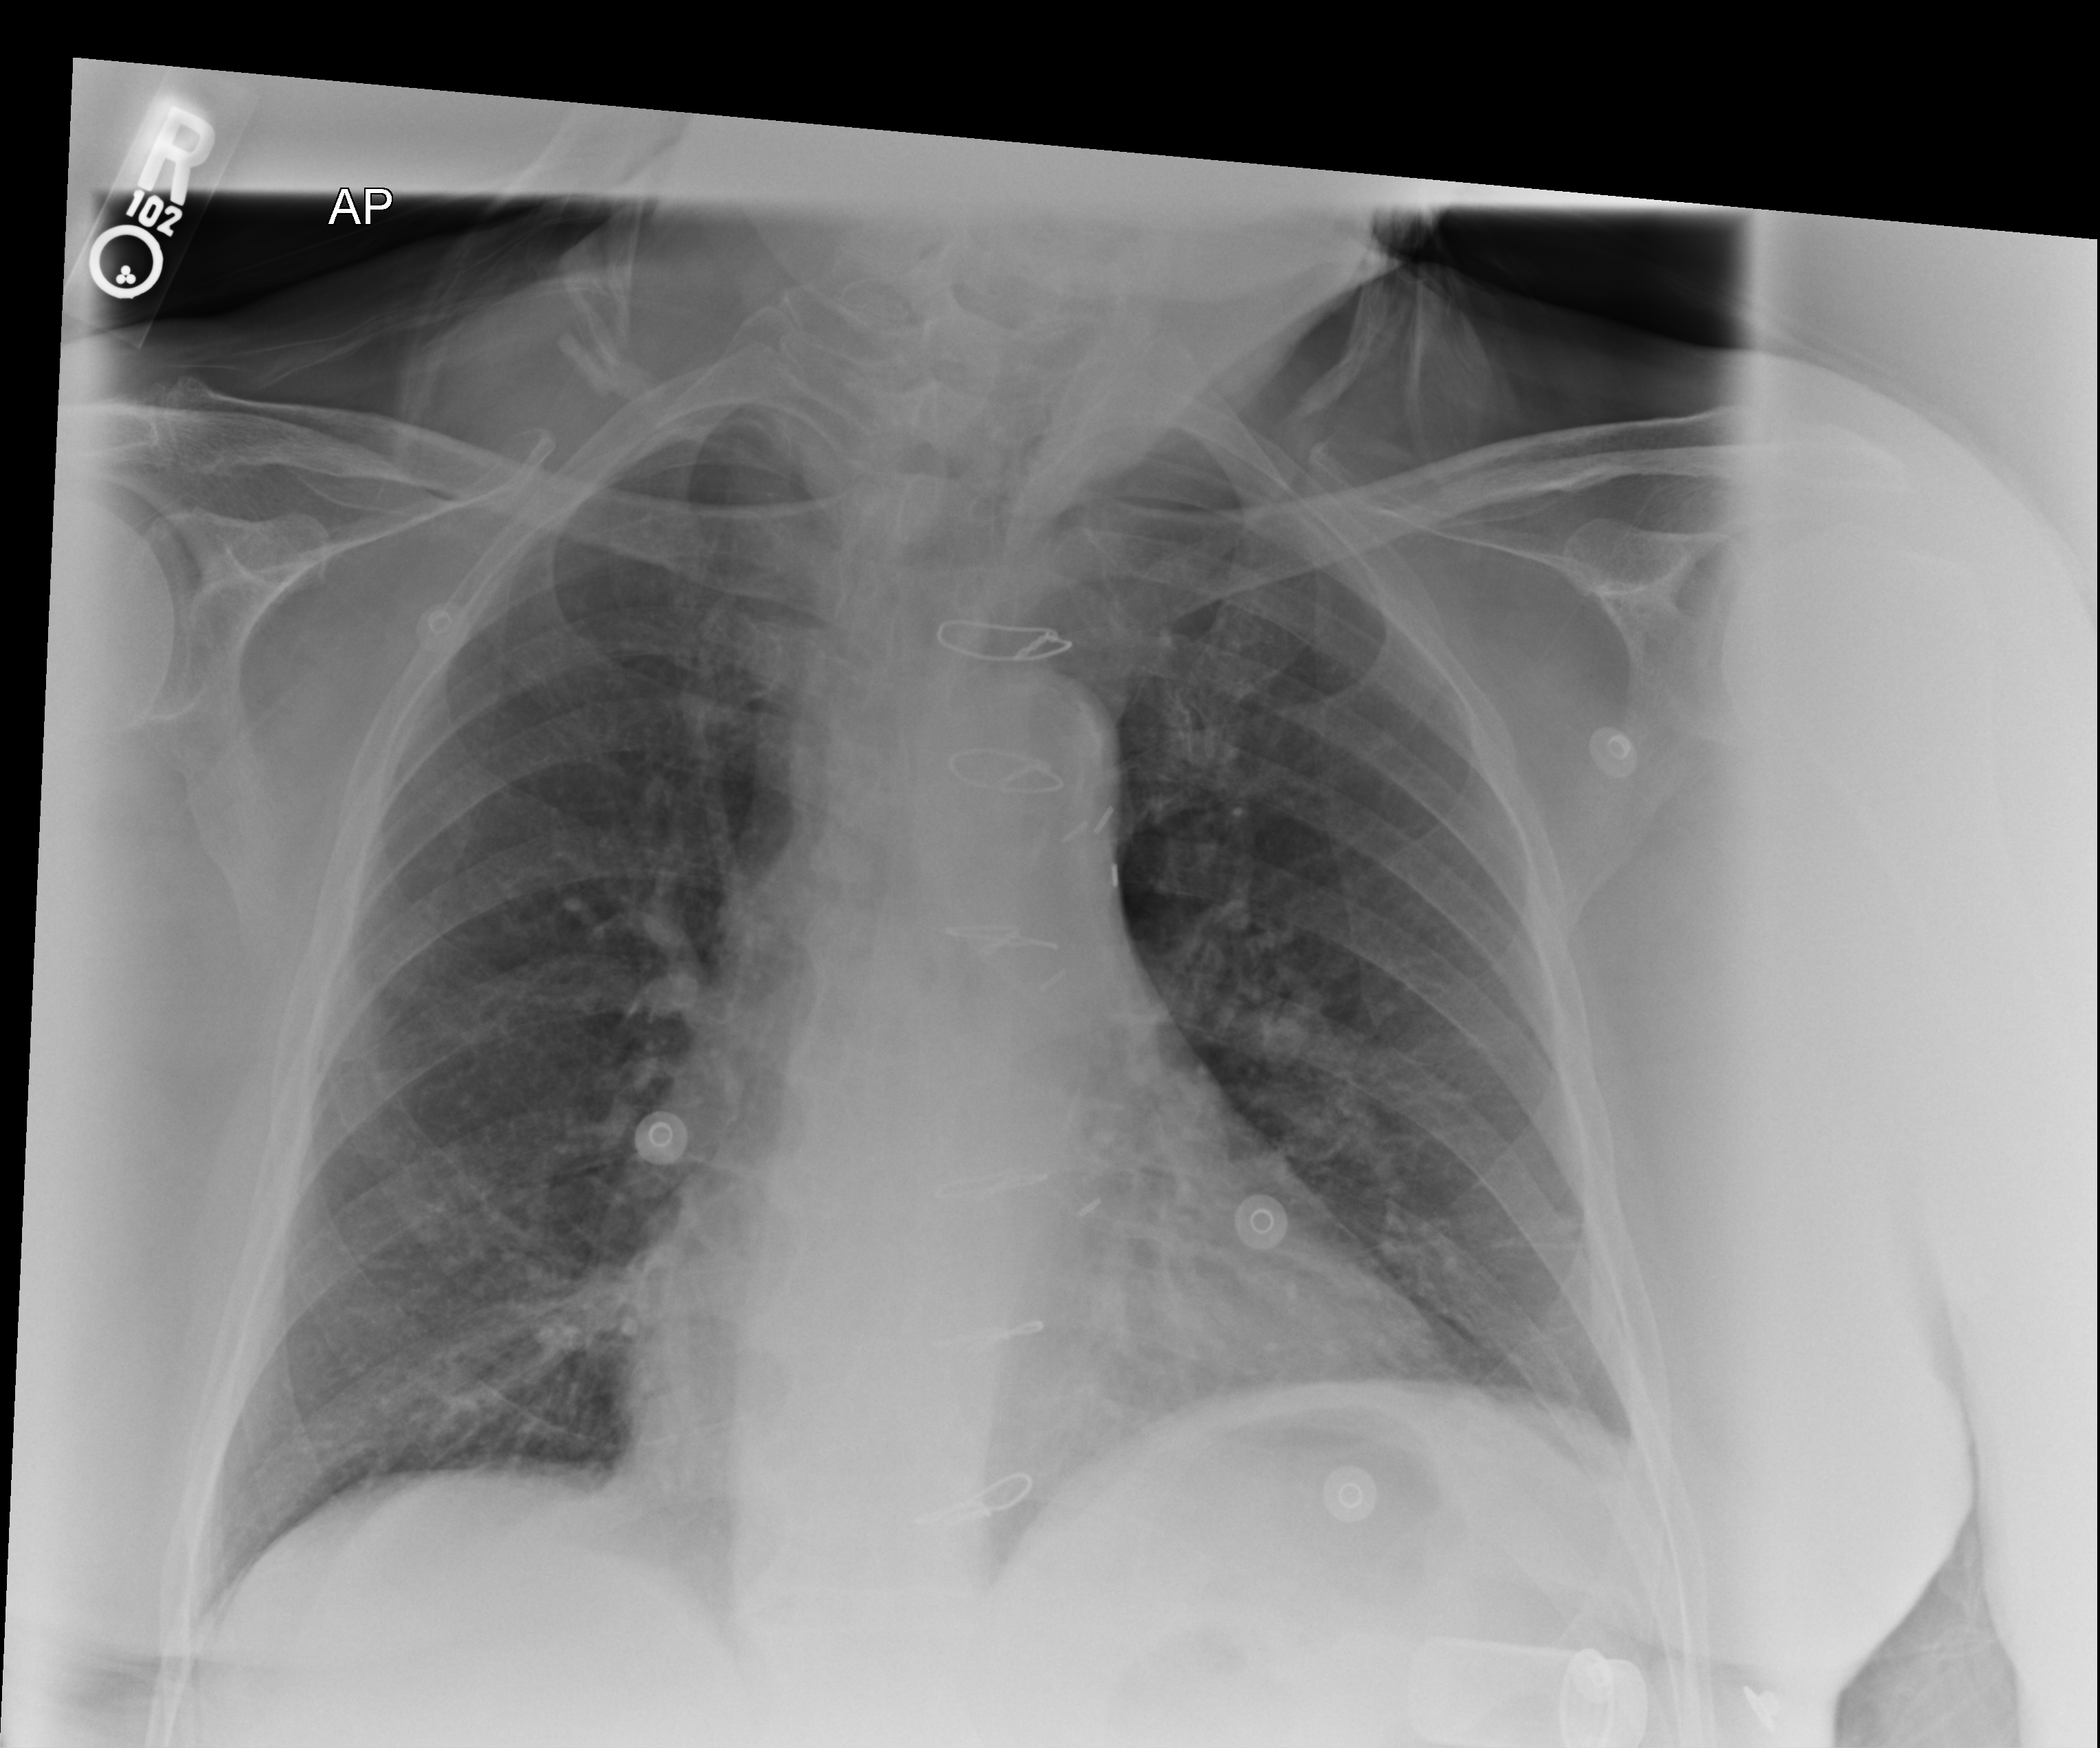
Frontal chest radiograph.
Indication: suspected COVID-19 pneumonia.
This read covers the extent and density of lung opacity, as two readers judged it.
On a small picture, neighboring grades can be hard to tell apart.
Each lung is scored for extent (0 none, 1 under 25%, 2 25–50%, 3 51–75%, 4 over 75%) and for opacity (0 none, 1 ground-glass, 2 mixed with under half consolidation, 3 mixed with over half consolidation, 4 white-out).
{"reads": [{"right_extent": 0, "right_opacity": 0, "left_extent": 0, "left_opacity": 0}, {"right_extent": 0, "right_opacity": 0, "left_extent": 0, "left_opacity": 0}]}